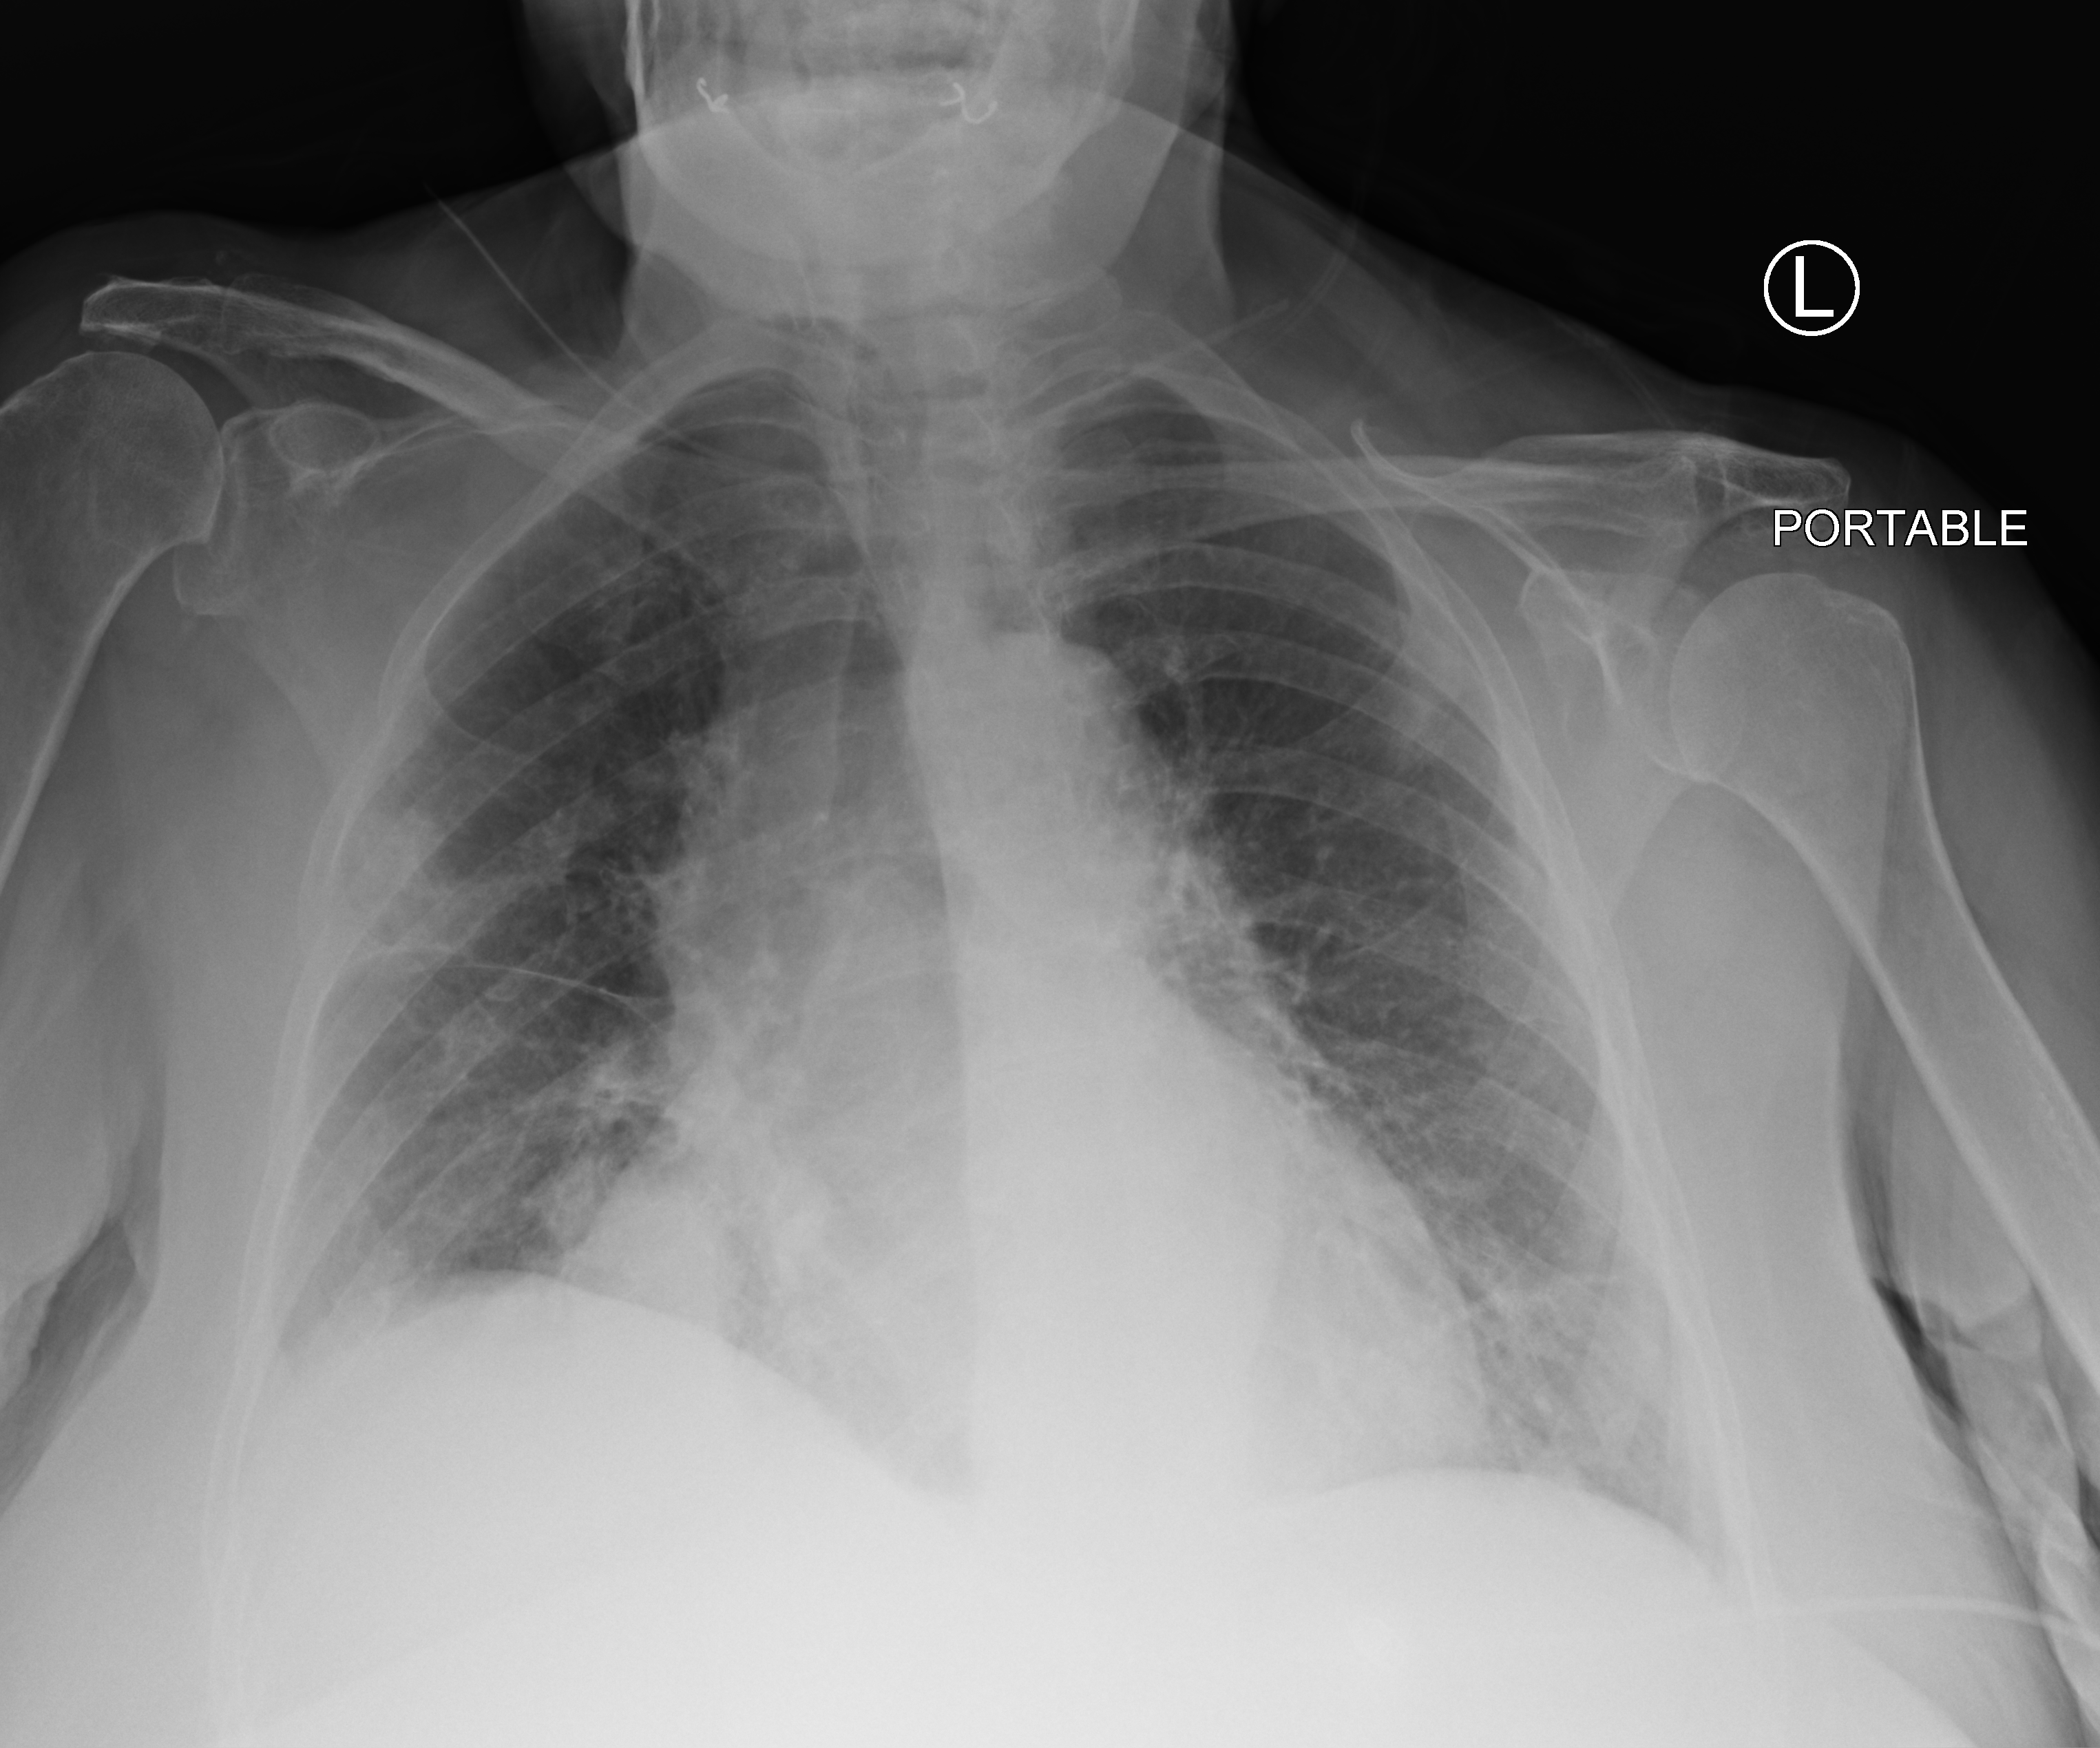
Frontal chest radiograph.
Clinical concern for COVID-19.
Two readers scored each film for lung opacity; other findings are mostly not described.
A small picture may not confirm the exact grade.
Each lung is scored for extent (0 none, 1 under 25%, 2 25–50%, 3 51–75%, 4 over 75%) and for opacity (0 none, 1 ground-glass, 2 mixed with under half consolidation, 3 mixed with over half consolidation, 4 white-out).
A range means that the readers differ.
Right lung extent 3, opacity 2; left lung extent 3–4, opacity 2. Mean totals: extent 6.5 of 8, opacity 4 of 8.